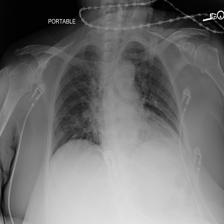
Frontal chest film.
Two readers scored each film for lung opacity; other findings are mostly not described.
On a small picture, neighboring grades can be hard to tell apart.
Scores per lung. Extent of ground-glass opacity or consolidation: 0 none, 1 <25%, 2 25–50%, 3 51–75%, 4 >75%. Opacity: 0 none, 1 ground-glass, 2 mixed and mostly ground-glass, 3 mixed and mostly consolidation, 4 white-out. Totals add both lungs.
{"reads": [{"right_extent": 0, "right_opacity": 0, "left_extent": 0, "left_opacity": 0}, {"right_extent": 0, "right_opacity": 0, "left_extent": 1, "left_opacity": 2}]}
Note: small left pleural effusion.